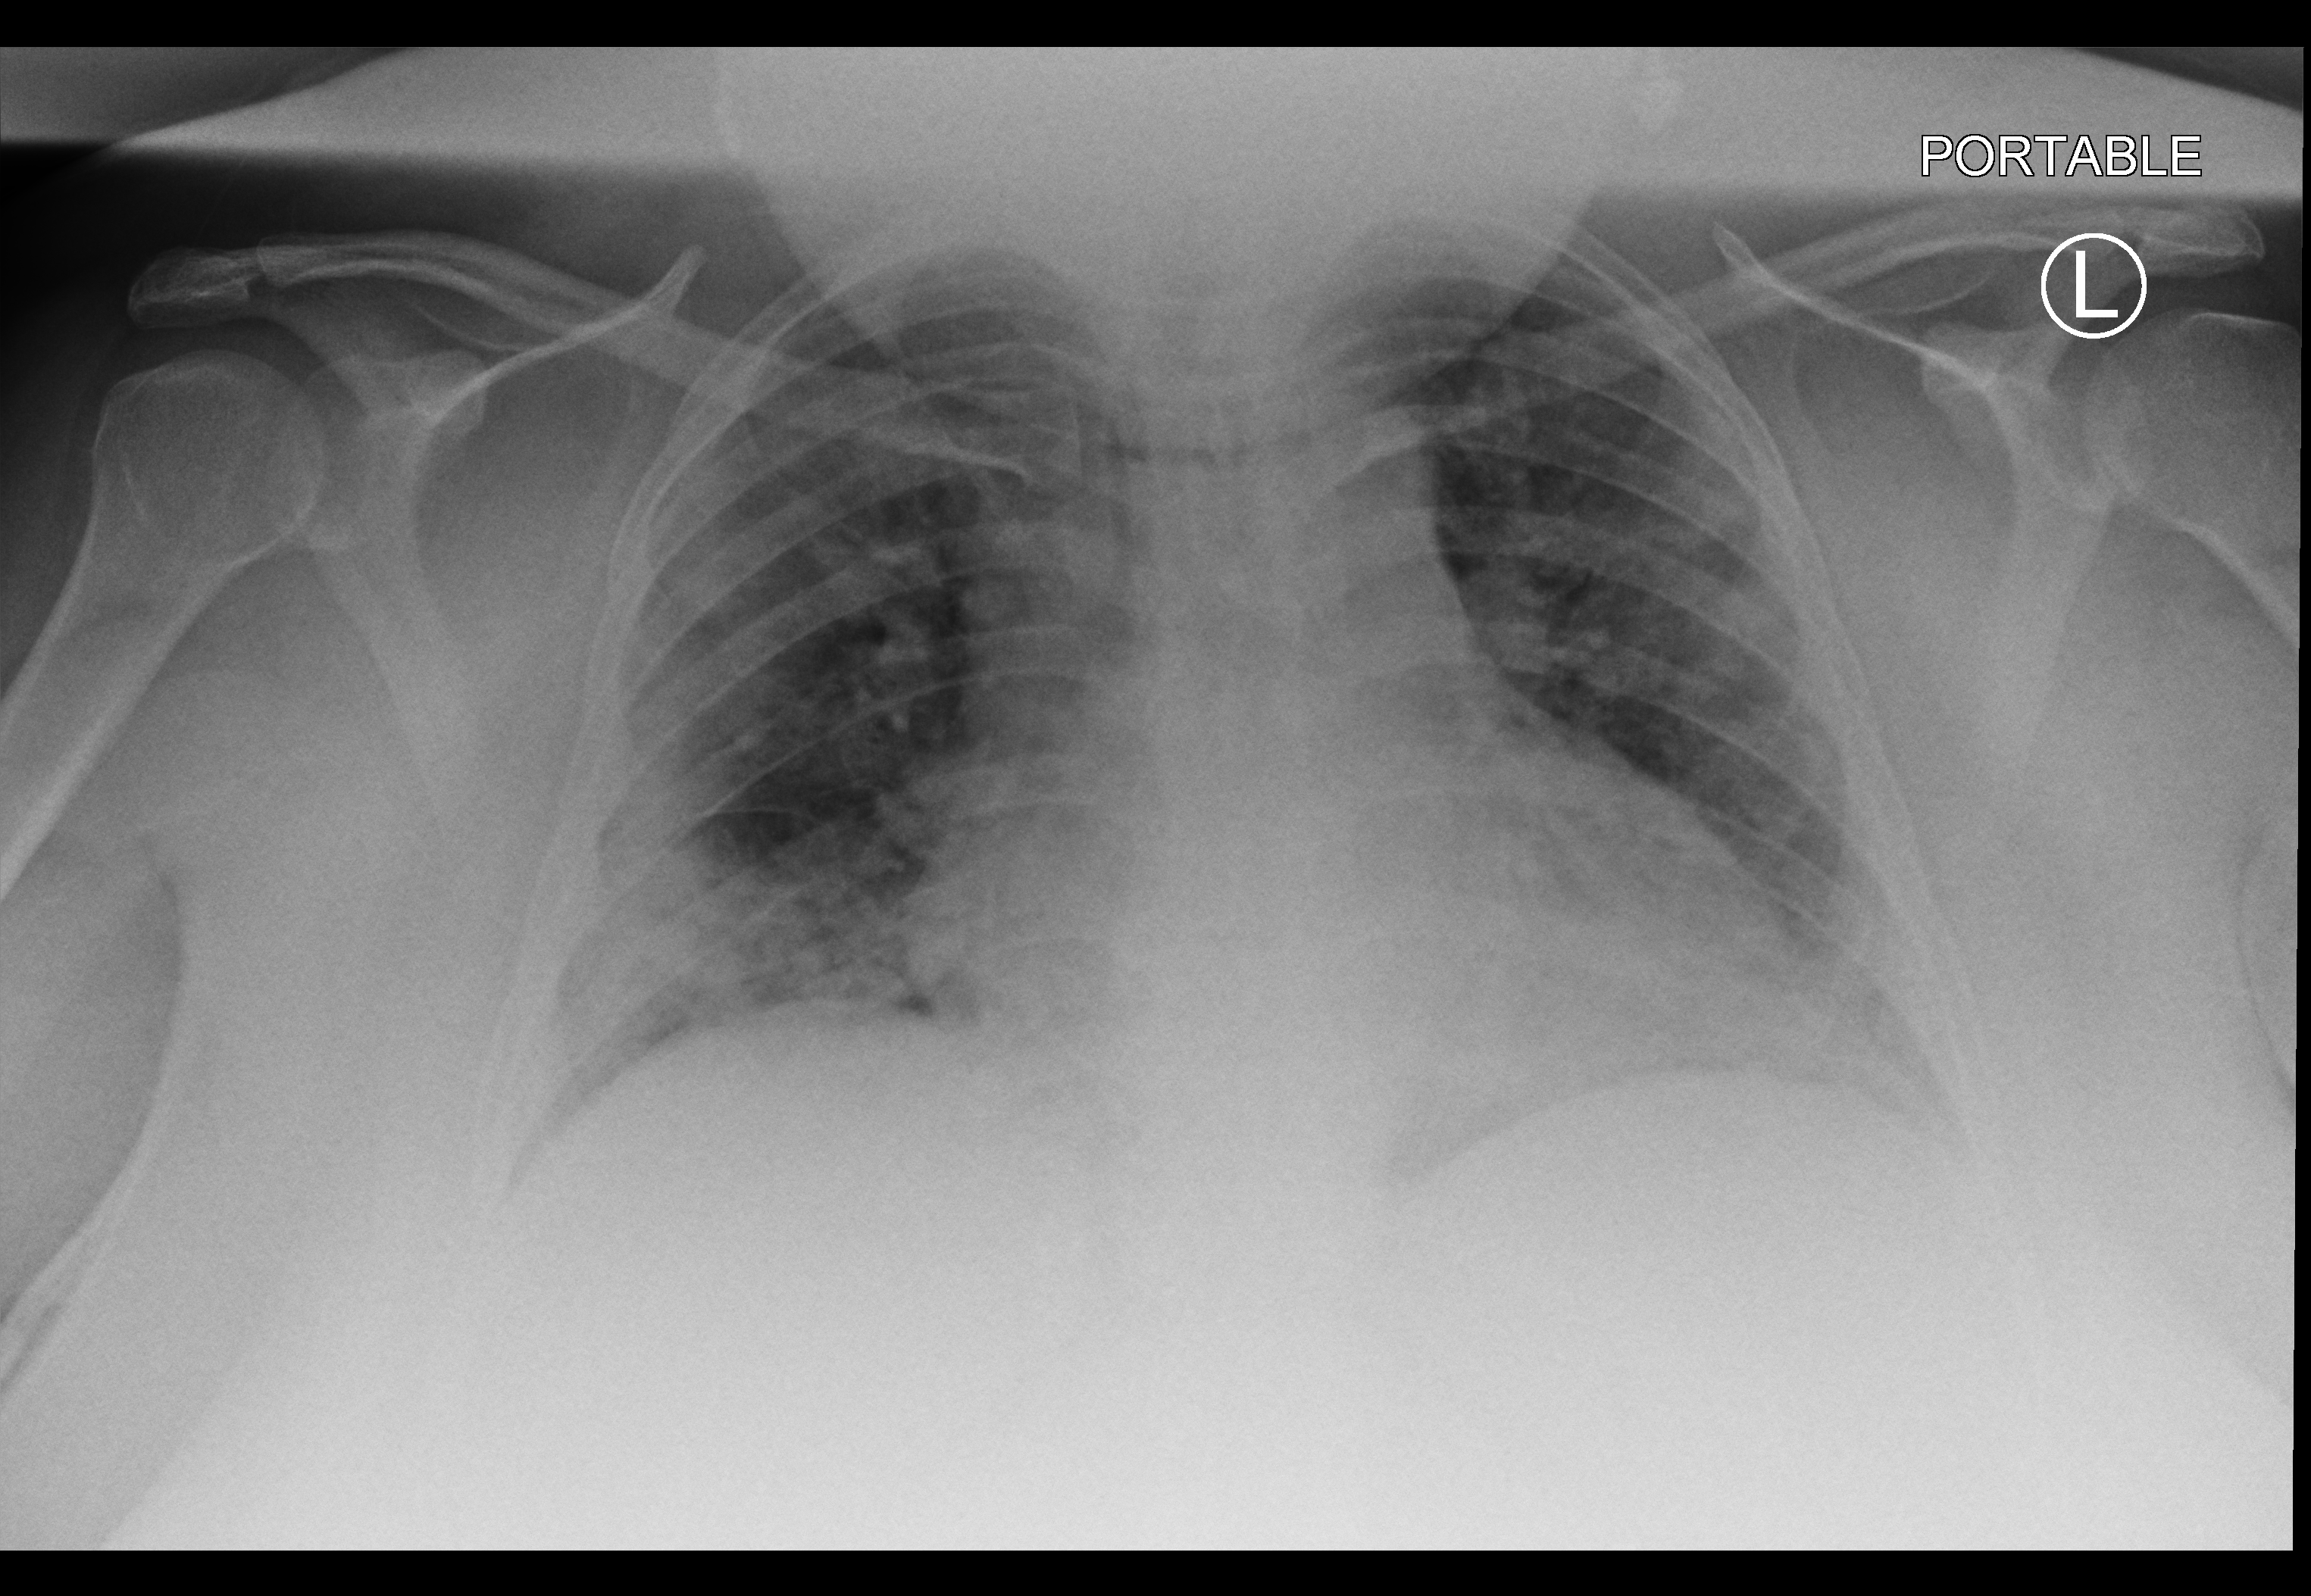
Chest X-ray, frontal view.
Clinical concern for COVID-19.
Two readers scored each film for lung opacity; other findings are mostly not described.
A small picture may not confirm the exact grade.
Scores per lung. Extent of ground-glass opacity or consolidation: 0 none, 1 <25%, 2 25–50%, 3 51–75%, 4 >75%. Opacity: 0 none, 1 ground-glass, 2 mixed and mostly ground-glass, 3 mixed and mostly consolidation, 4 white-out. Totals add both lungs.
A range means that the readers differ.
Right lung extent 2–3, opacity 1–3; left lung extent 2–3, opacity 1. Mean totals: extent 5 of 8, opacity 3 of 8.